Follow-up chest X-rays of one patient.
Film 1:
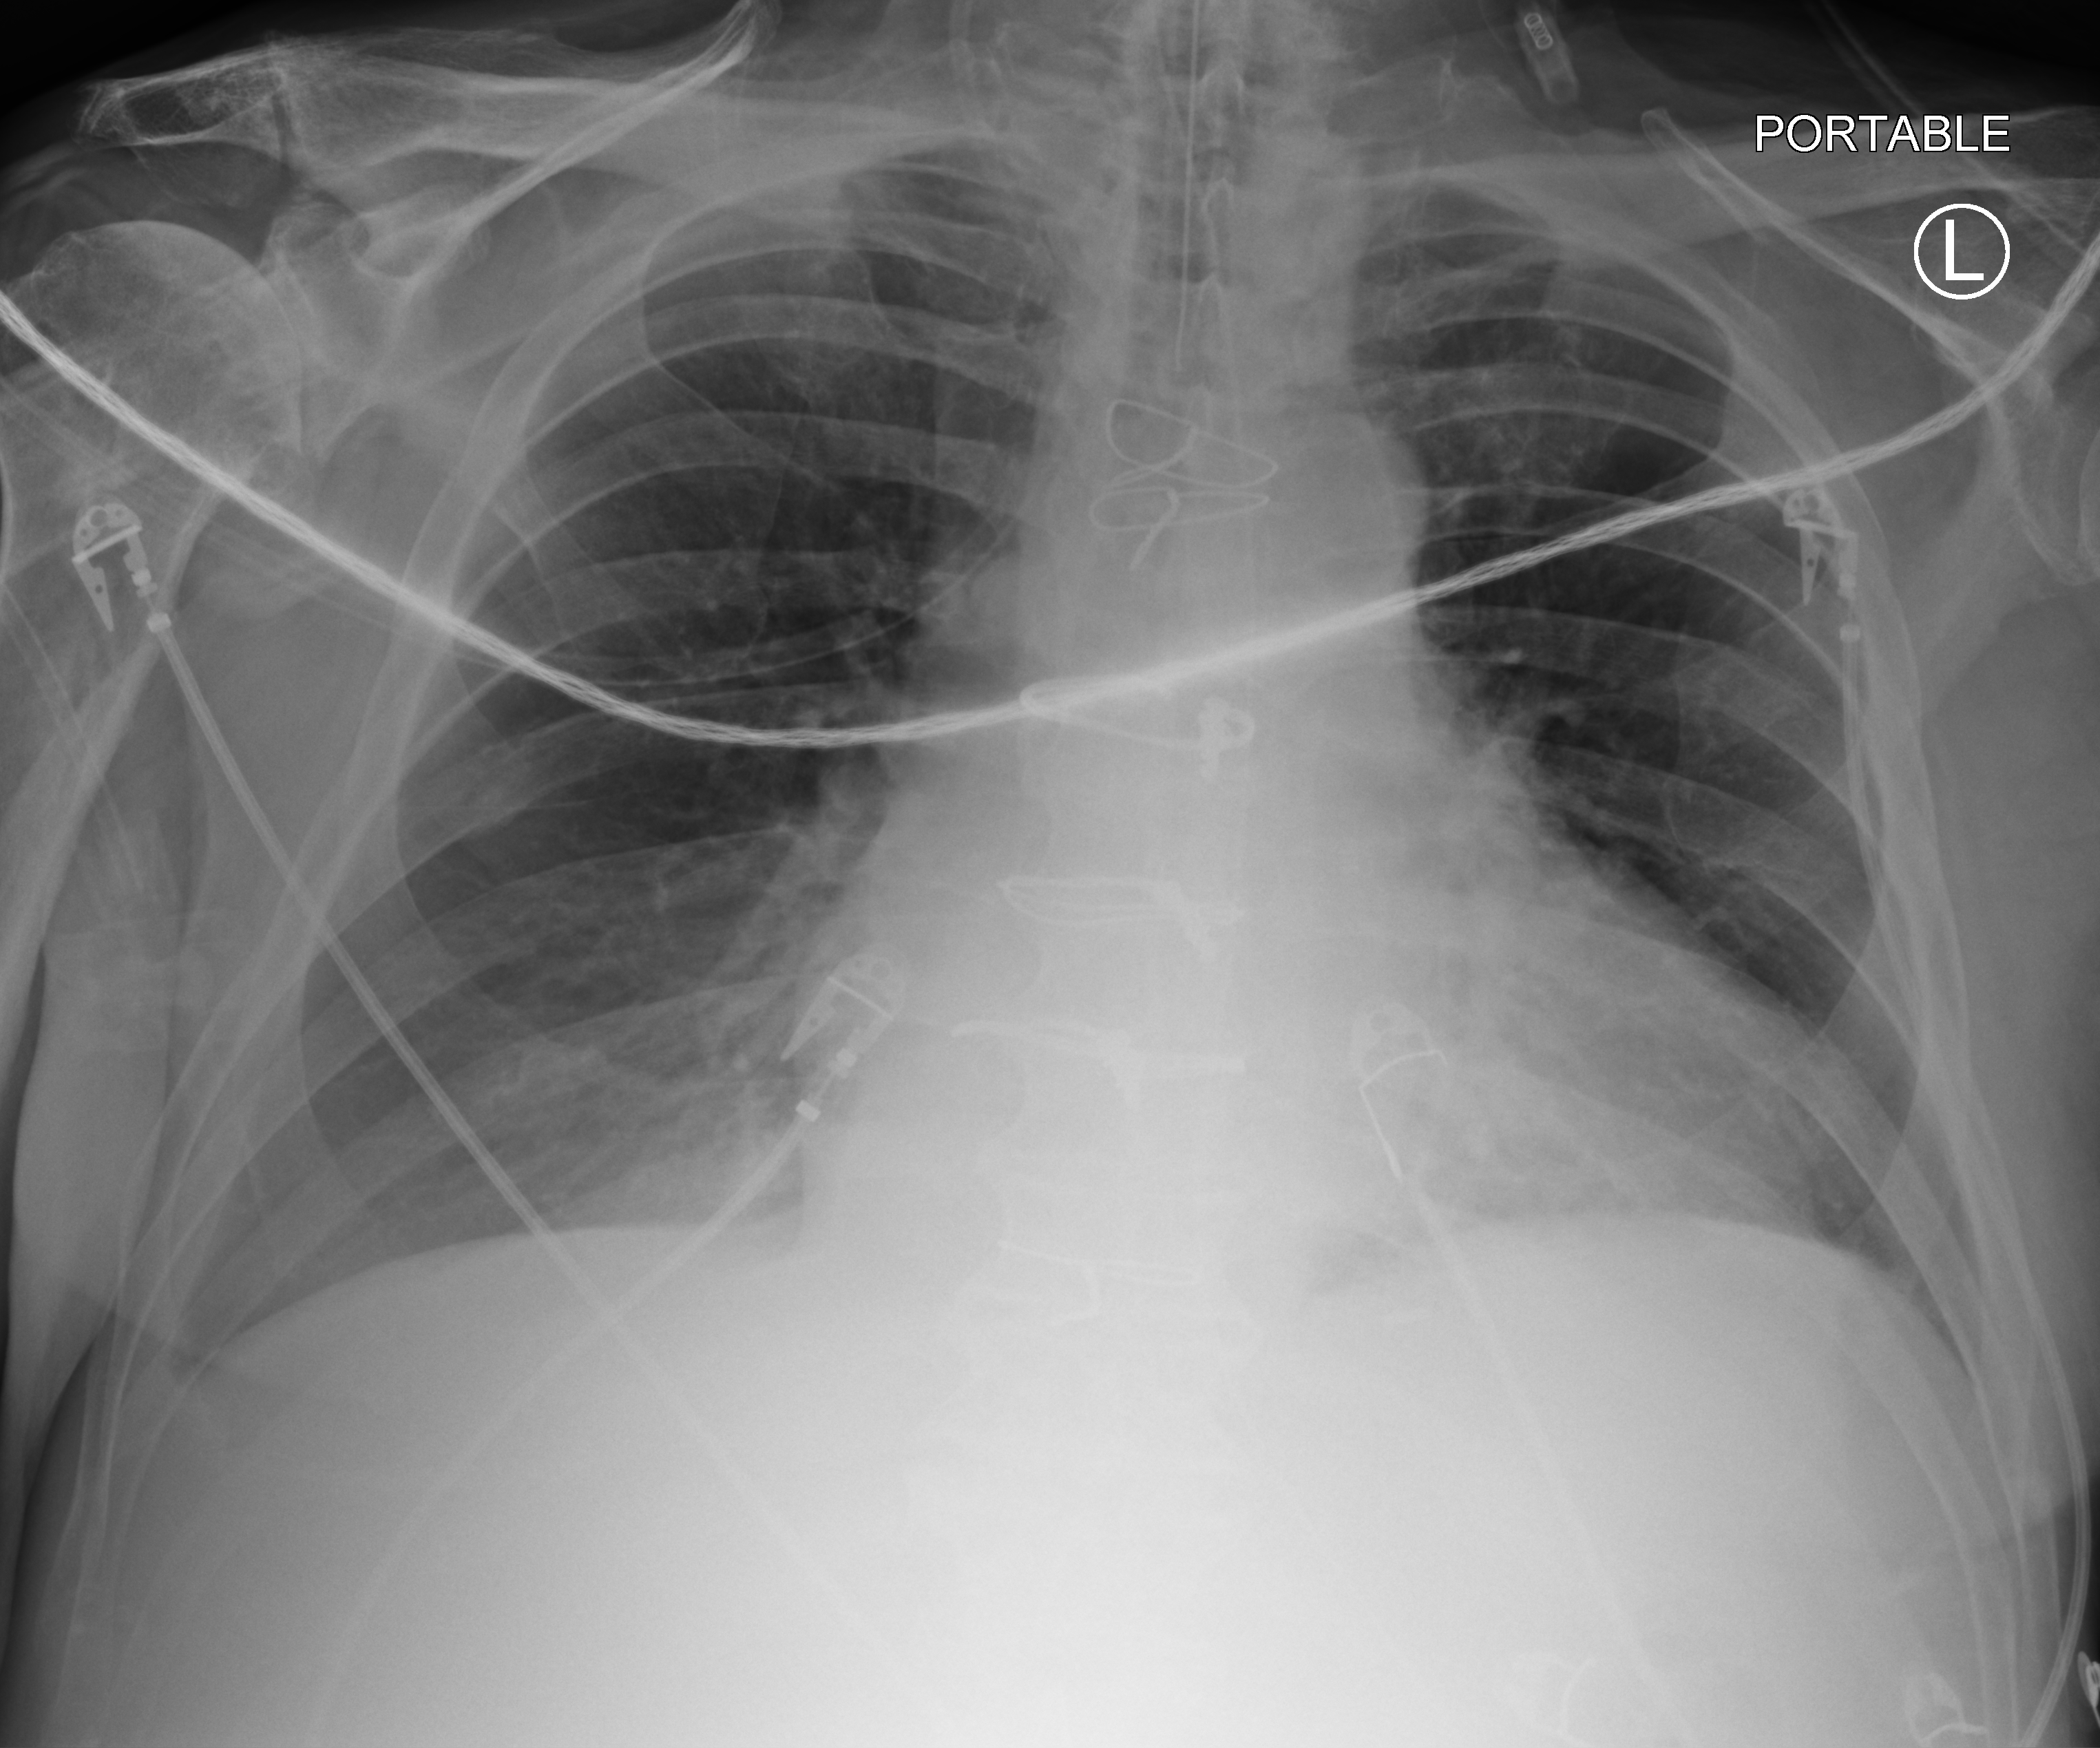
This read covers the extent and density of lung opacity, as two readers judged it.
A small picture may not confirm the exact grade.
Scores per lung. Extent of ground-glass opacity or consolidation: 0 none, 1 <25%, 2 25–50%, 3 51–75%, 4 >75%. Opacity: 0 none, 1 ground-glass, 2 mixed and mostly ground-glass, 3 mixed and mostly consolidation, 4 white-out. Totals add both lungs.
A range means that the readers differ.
Right lung extent 2–3, opacity 1–2; left lung extent 1–2, opacity 1–2. Mean totals: extent 4 of 8, opacity 3 of 8.
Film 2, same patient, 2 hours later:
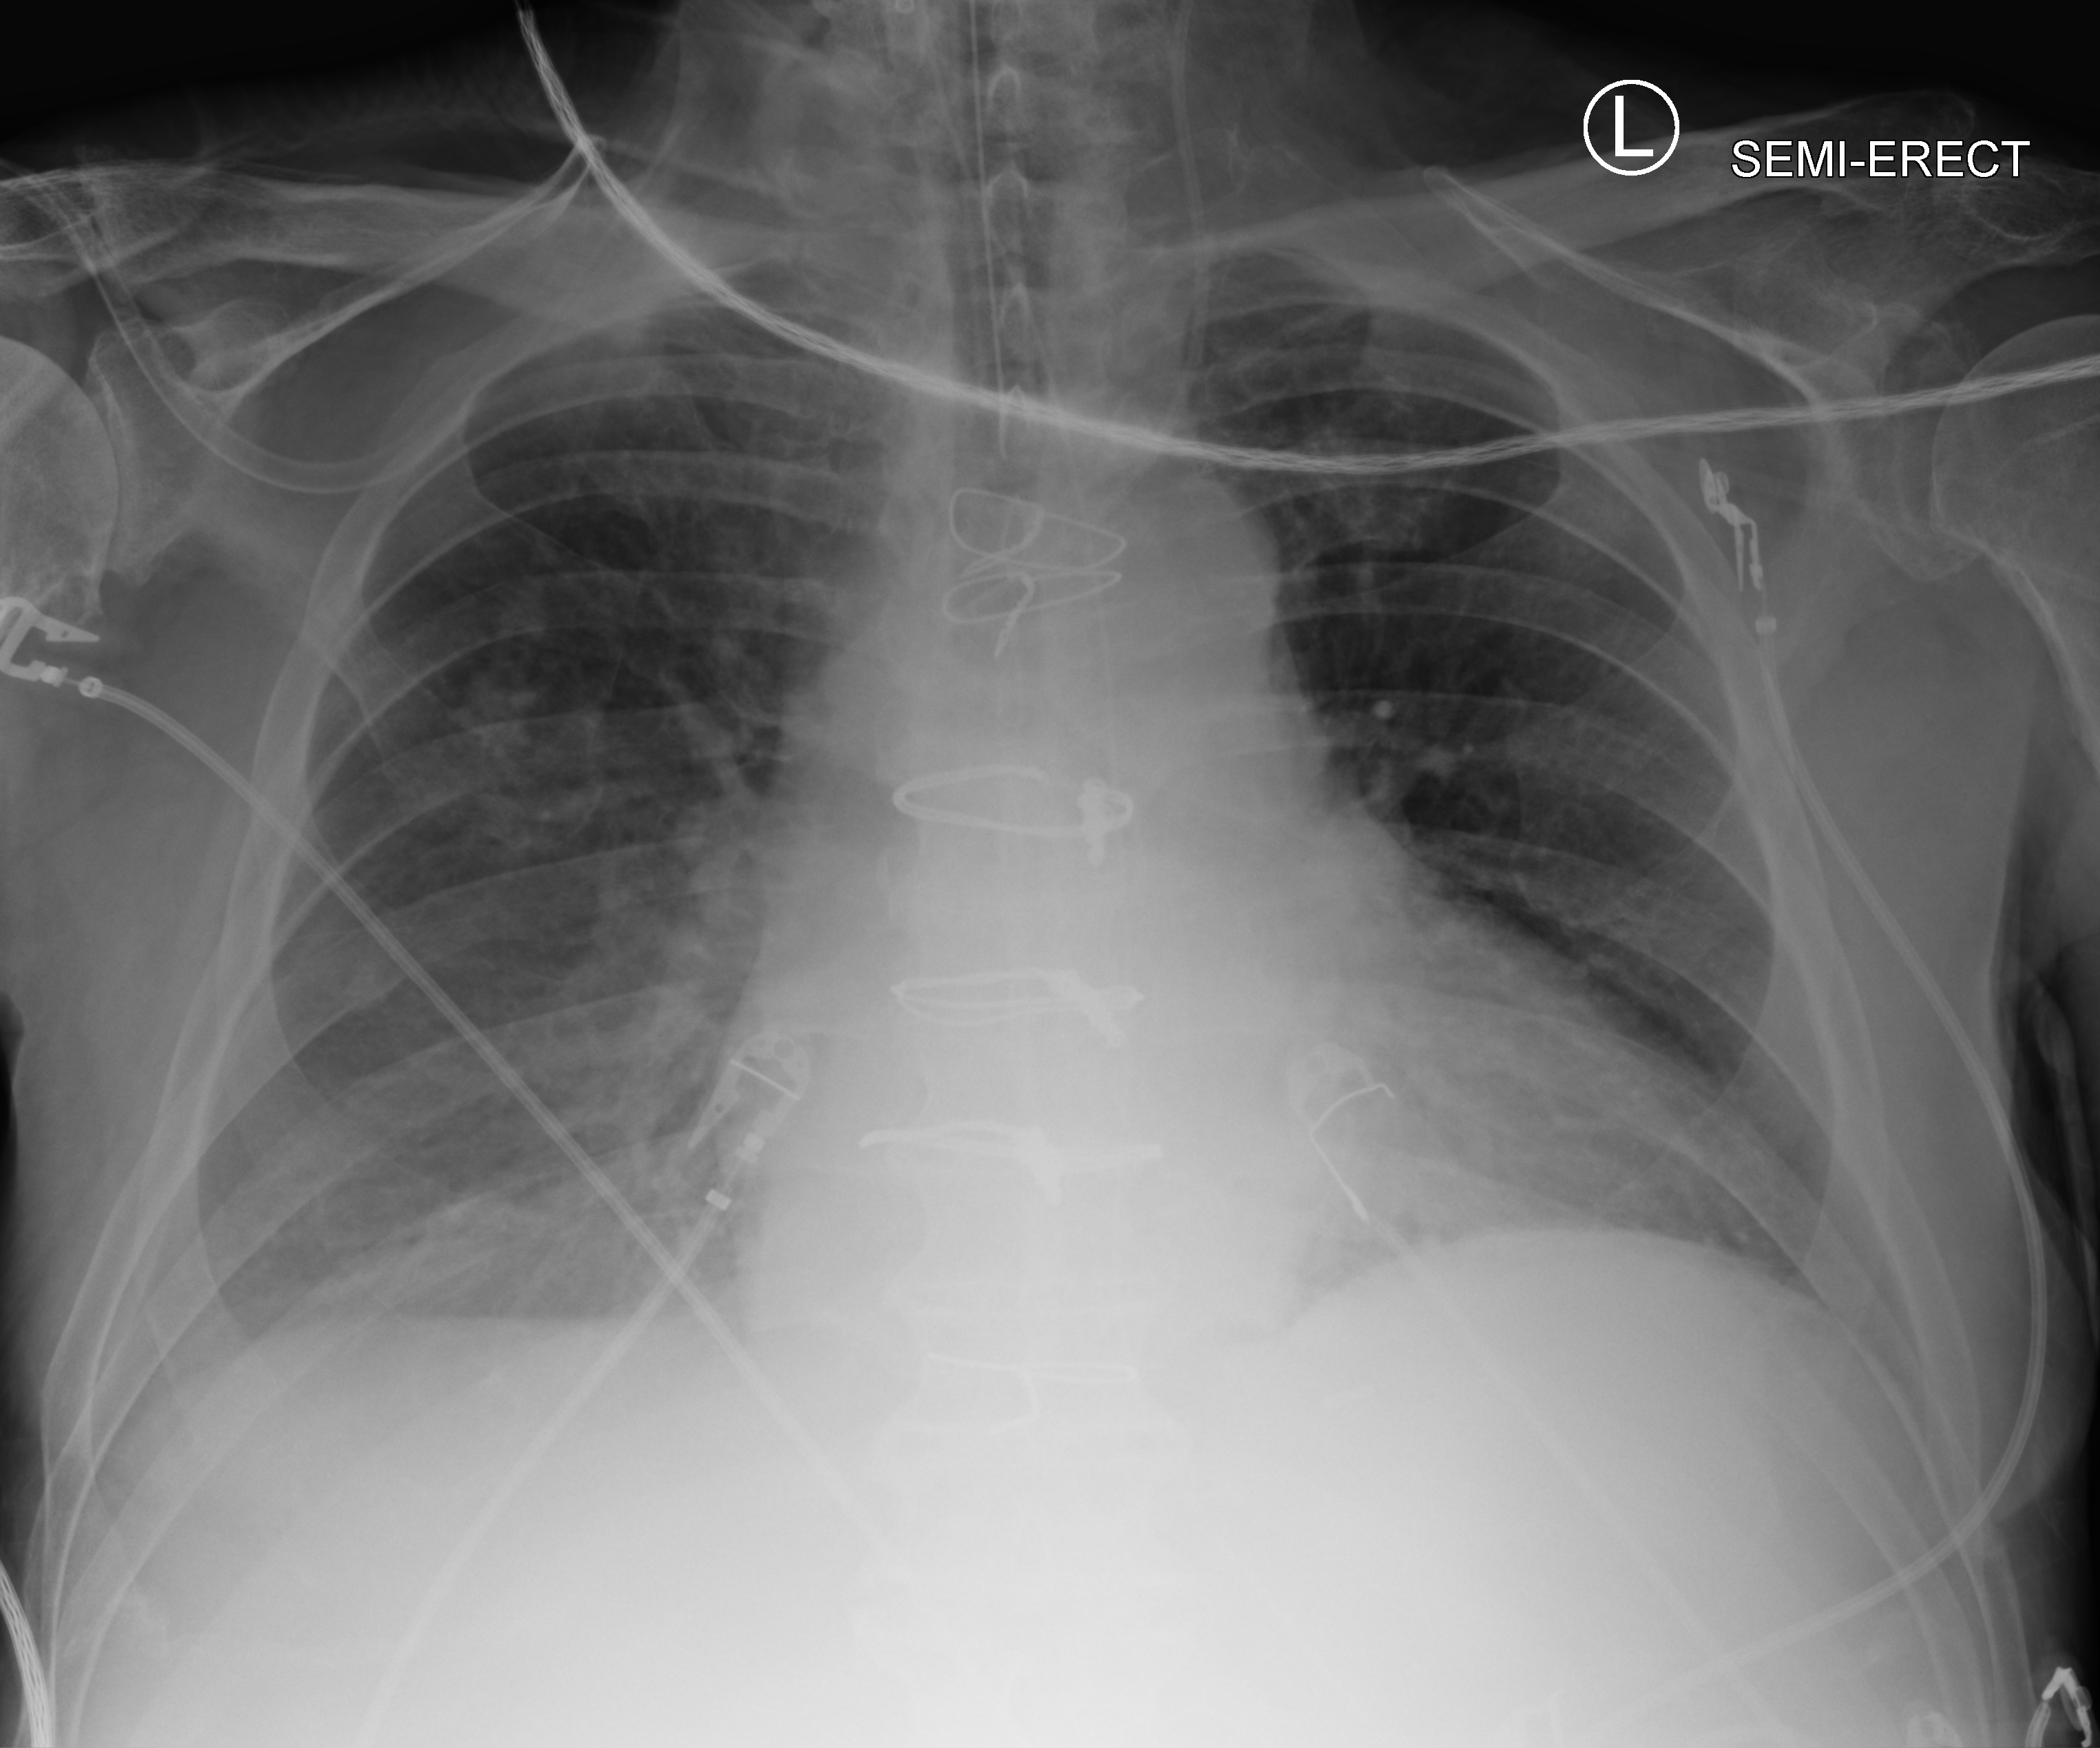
Right lung extent 3, opacity 2; left lung extent 1–2, opacity 1. Mean totals: extent 4.5 of 8, opacity 3 of 8.
Mean total extent rose from 4 of 8 on the first film to 4.5 on the last.